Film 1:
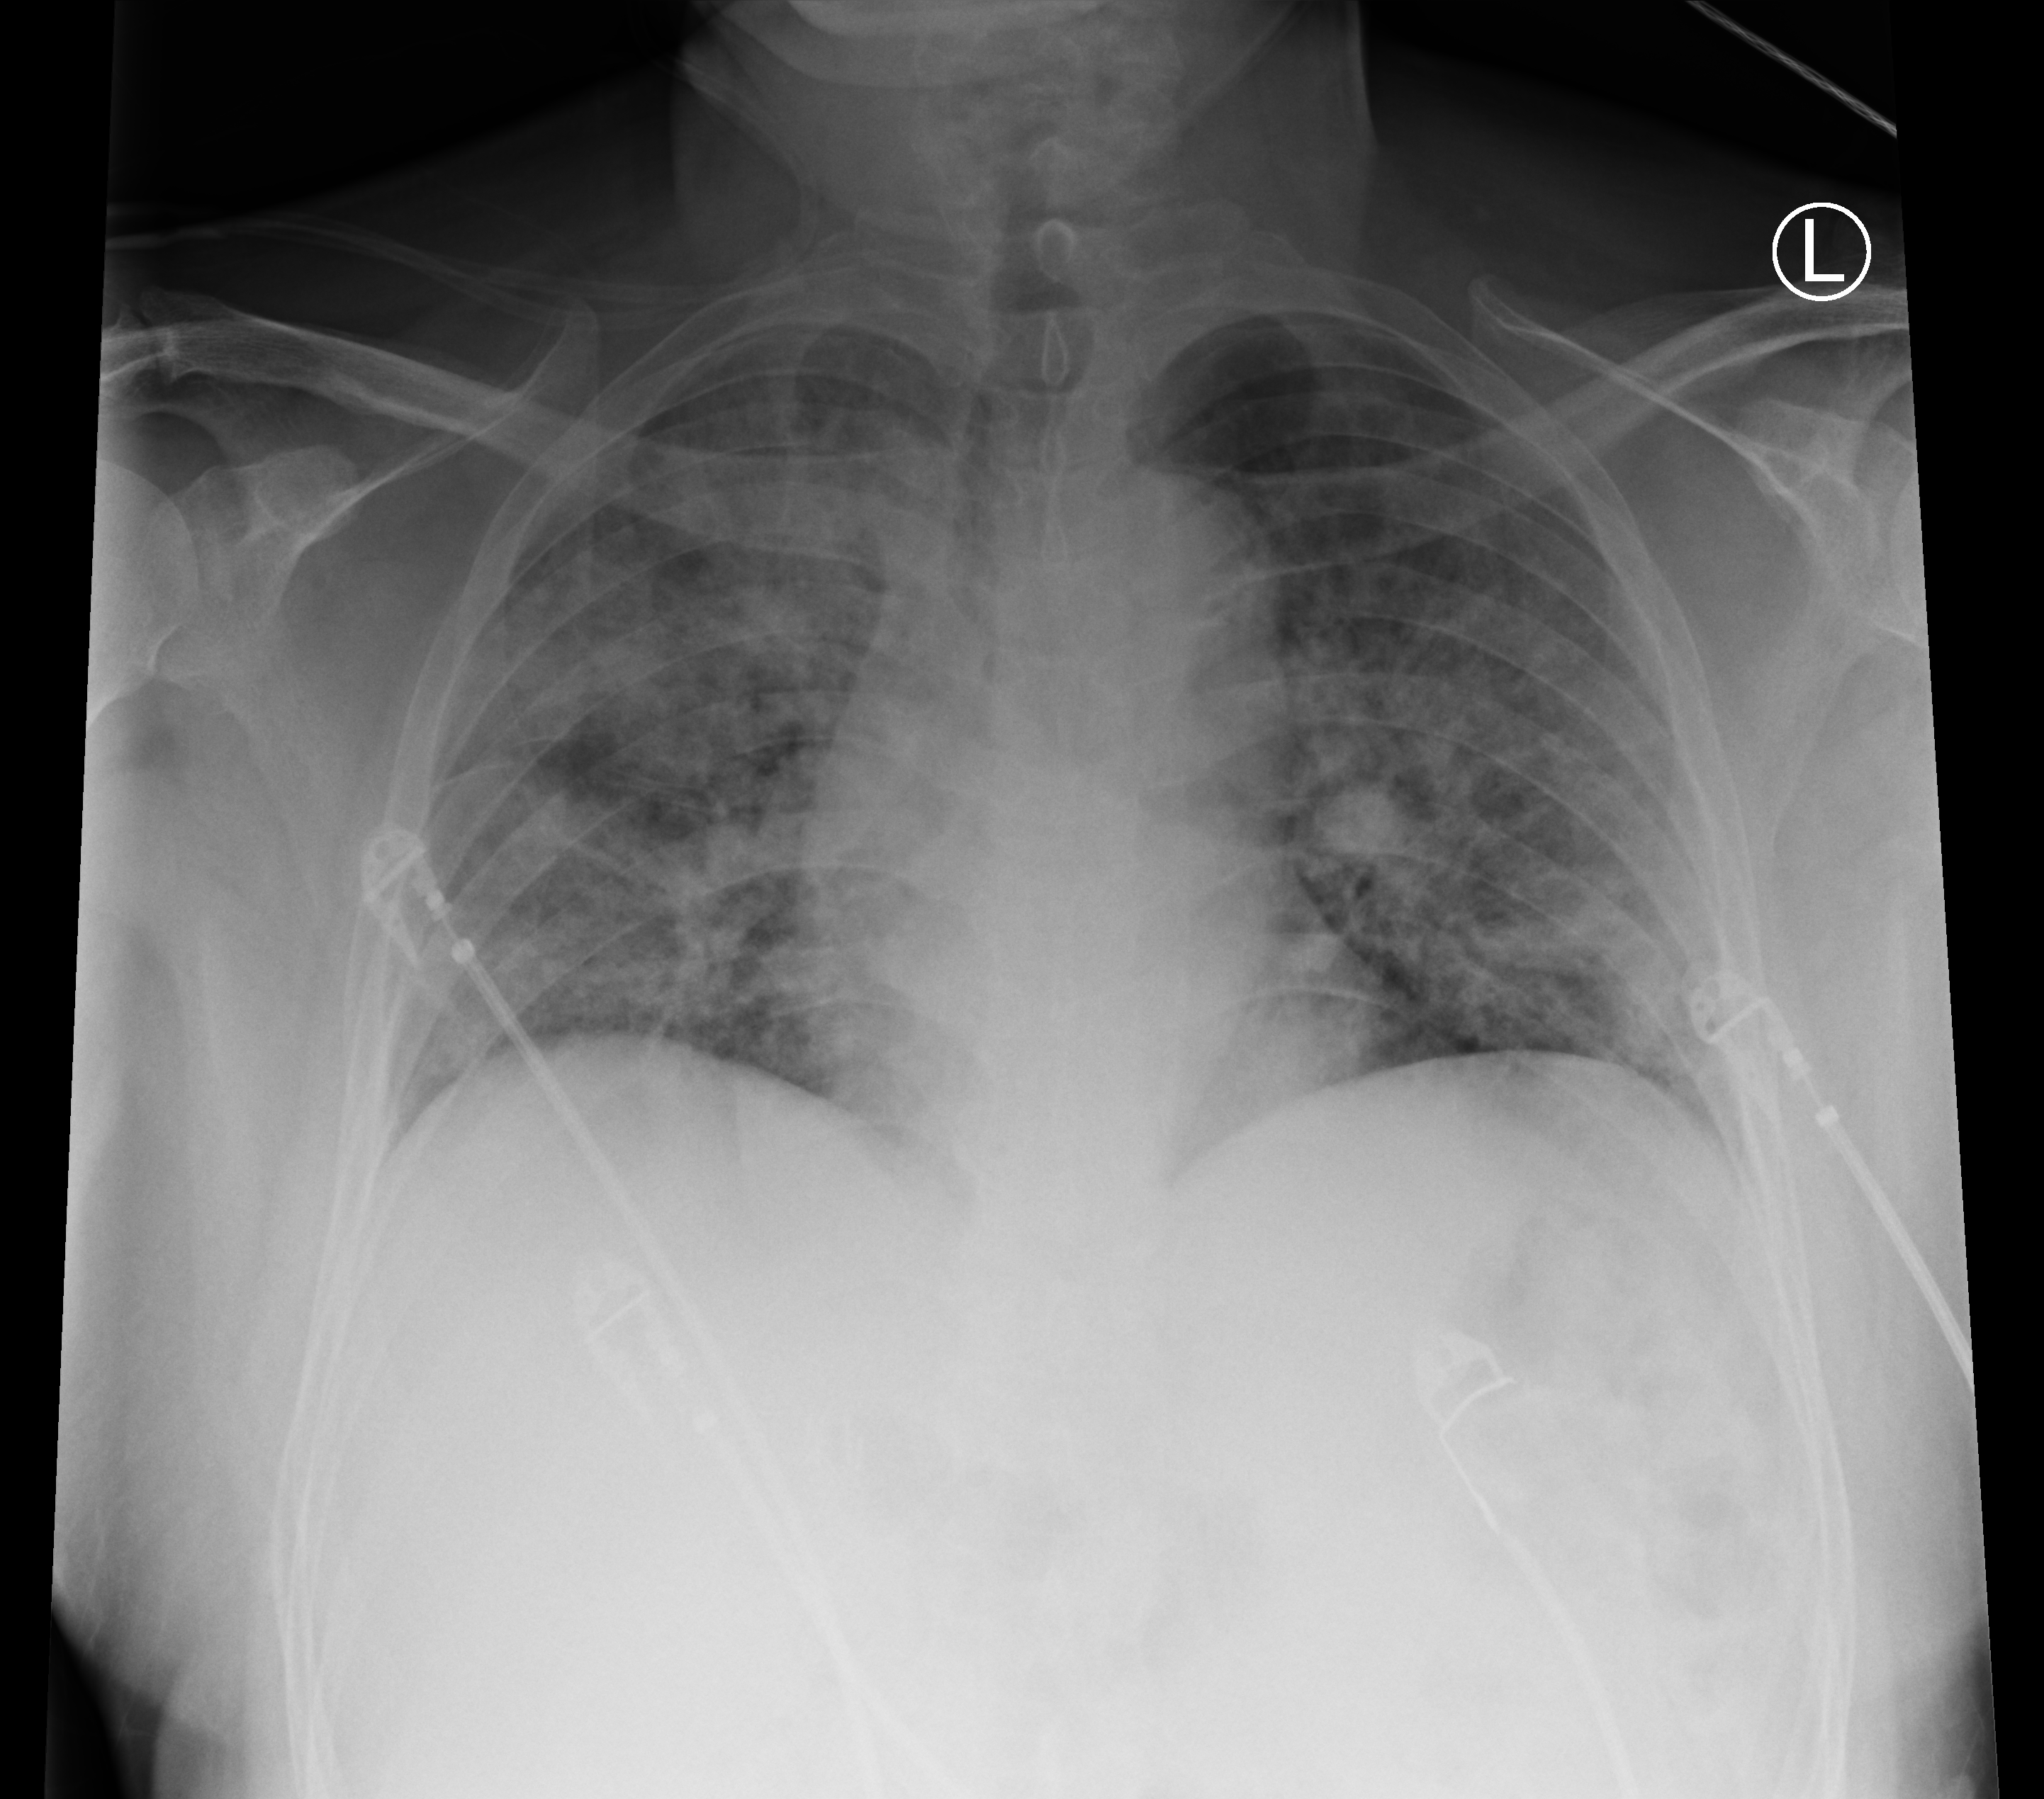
Frontal chest film.
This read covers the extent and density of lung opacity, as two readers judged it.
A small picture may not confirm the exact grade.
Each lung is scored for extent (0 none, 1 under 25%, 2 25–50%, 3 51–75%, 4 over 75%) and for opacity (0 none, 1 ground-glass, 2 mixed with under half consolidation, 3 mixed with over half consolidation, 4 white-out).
{"reads": [{"right_extent": 4, "right_opacity": 2, "left_extent": 3, "left_opacity": 2}, {"right_extent": 4, "right_opacity": 2, "left_extent": 3, "left_opacity": 2}]}
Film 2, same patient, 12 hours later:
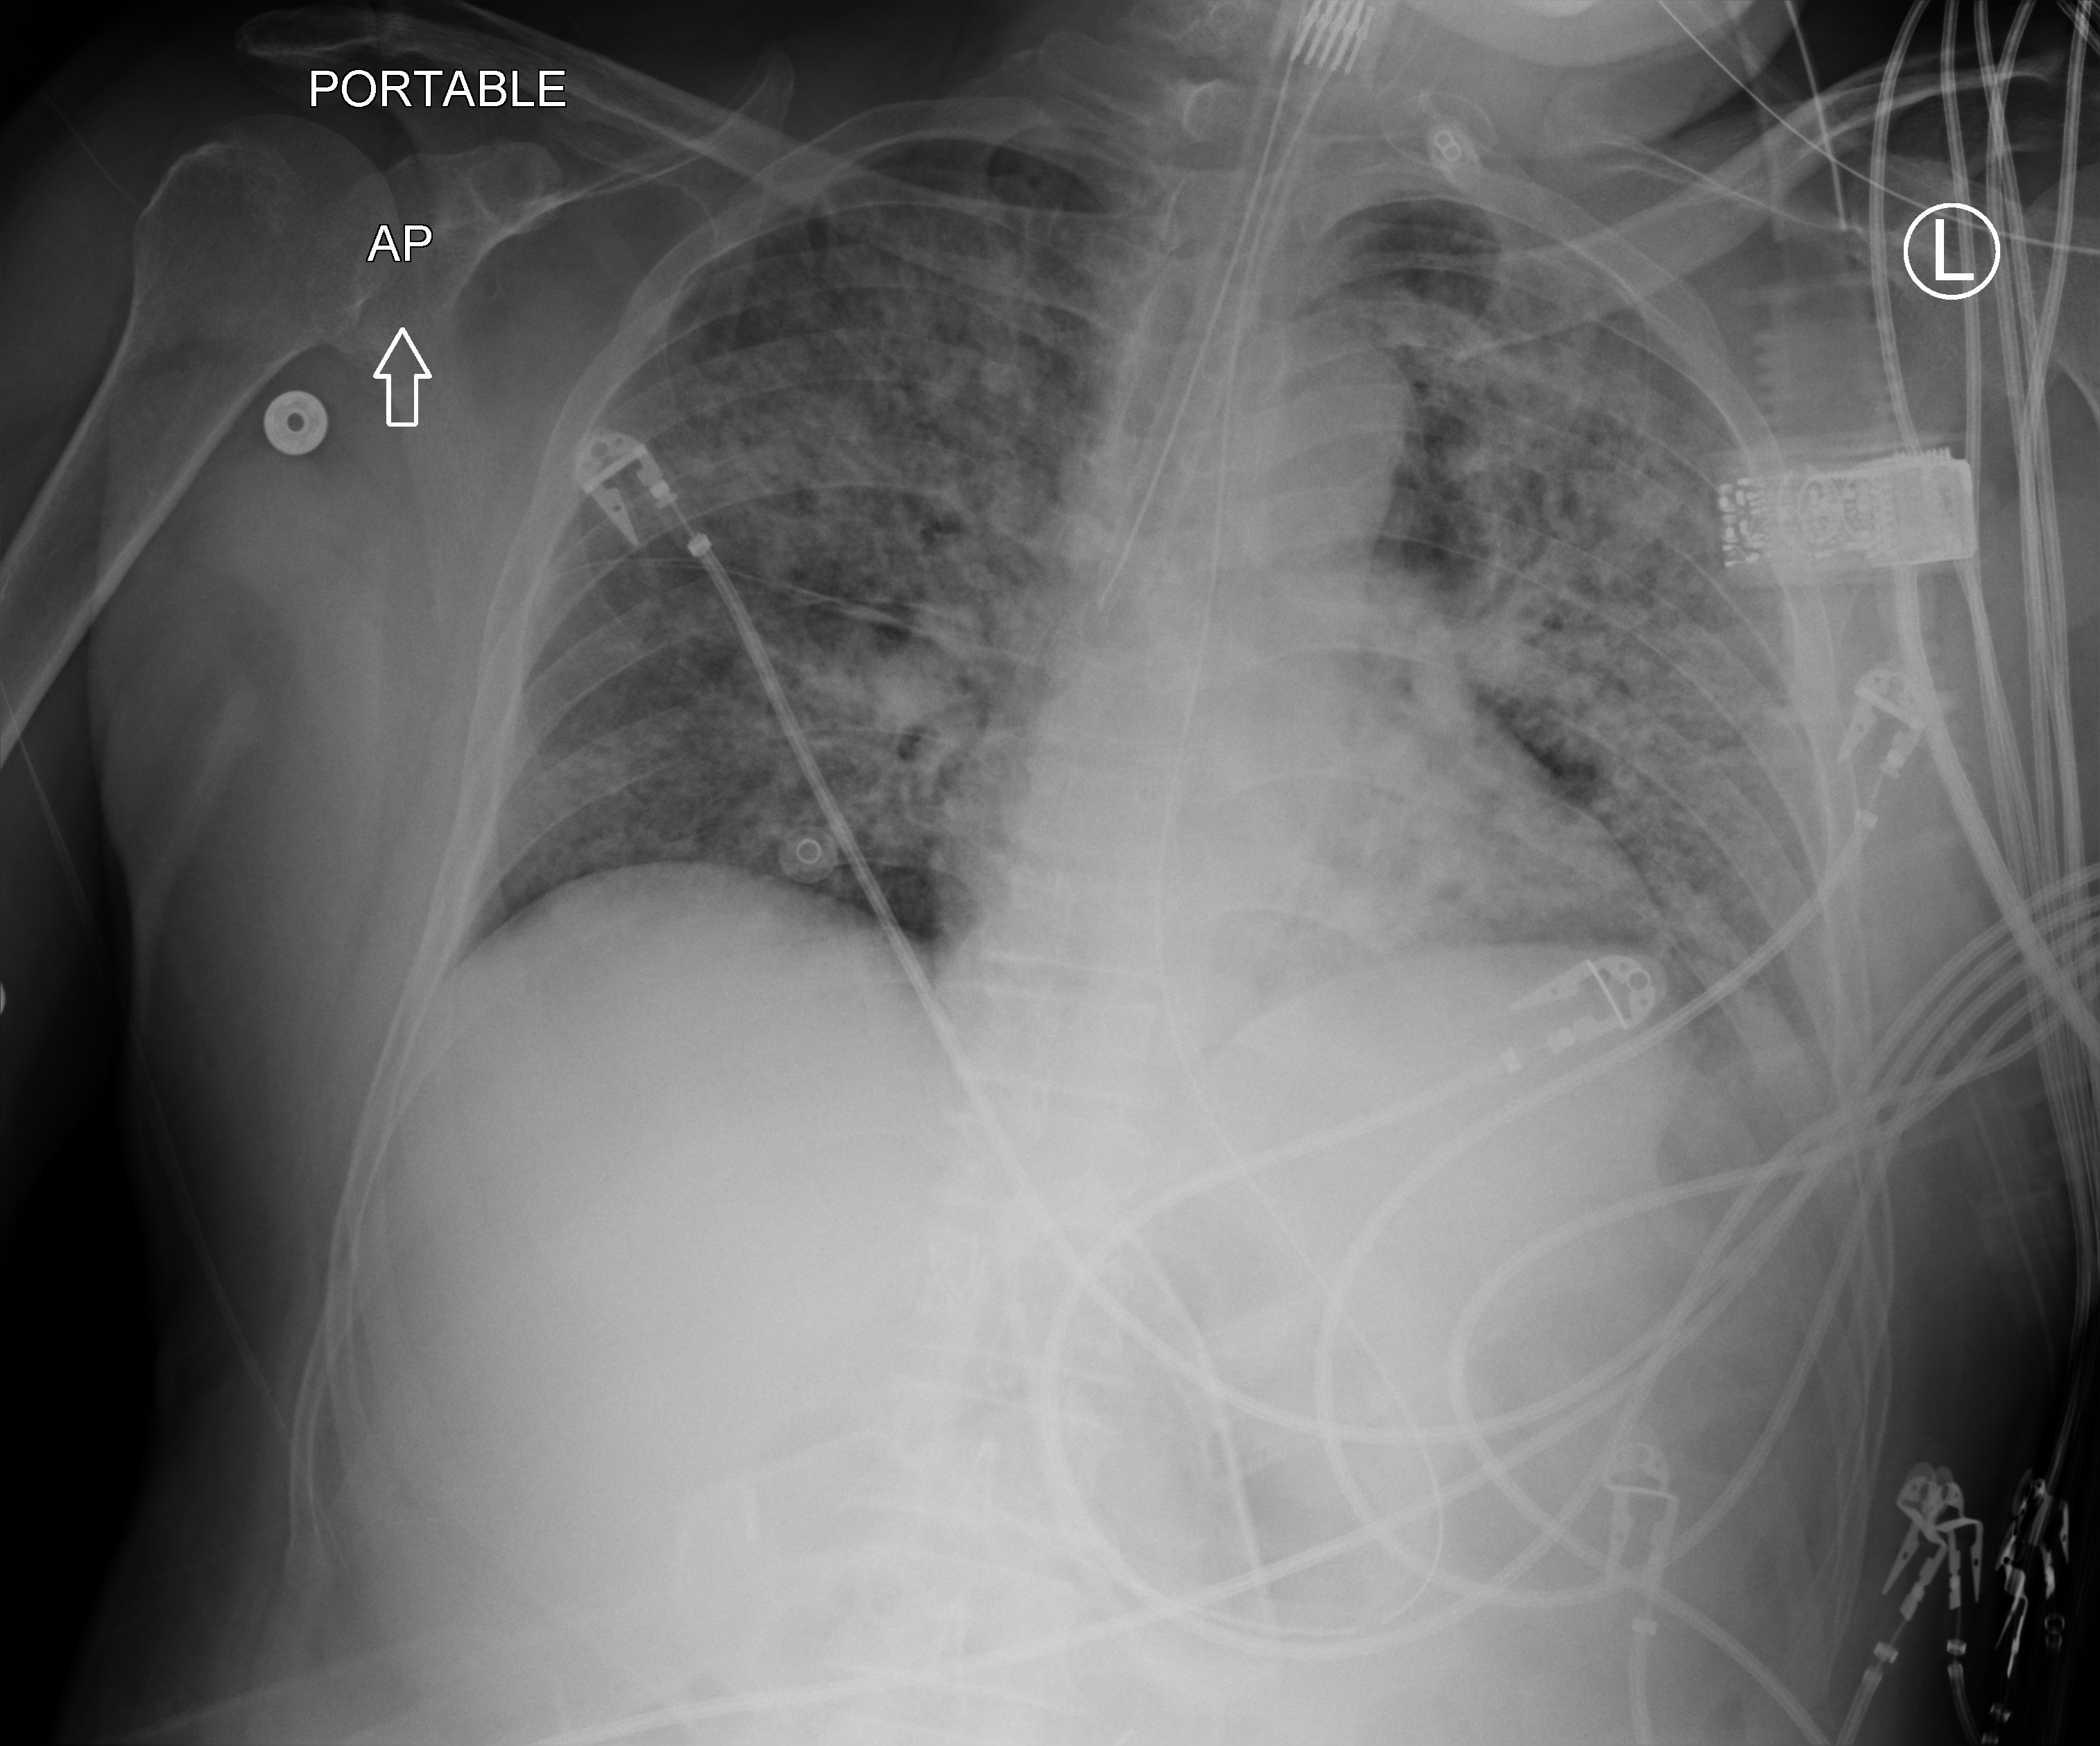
{"reads": [{"right_extent": 4, "right_opacity": 3, "left_extent": 4, "left_opacity": 3}, {"right_extent": 4, "right_opacity": 2, "left_extent": 4, "left_opacity": 2}]}
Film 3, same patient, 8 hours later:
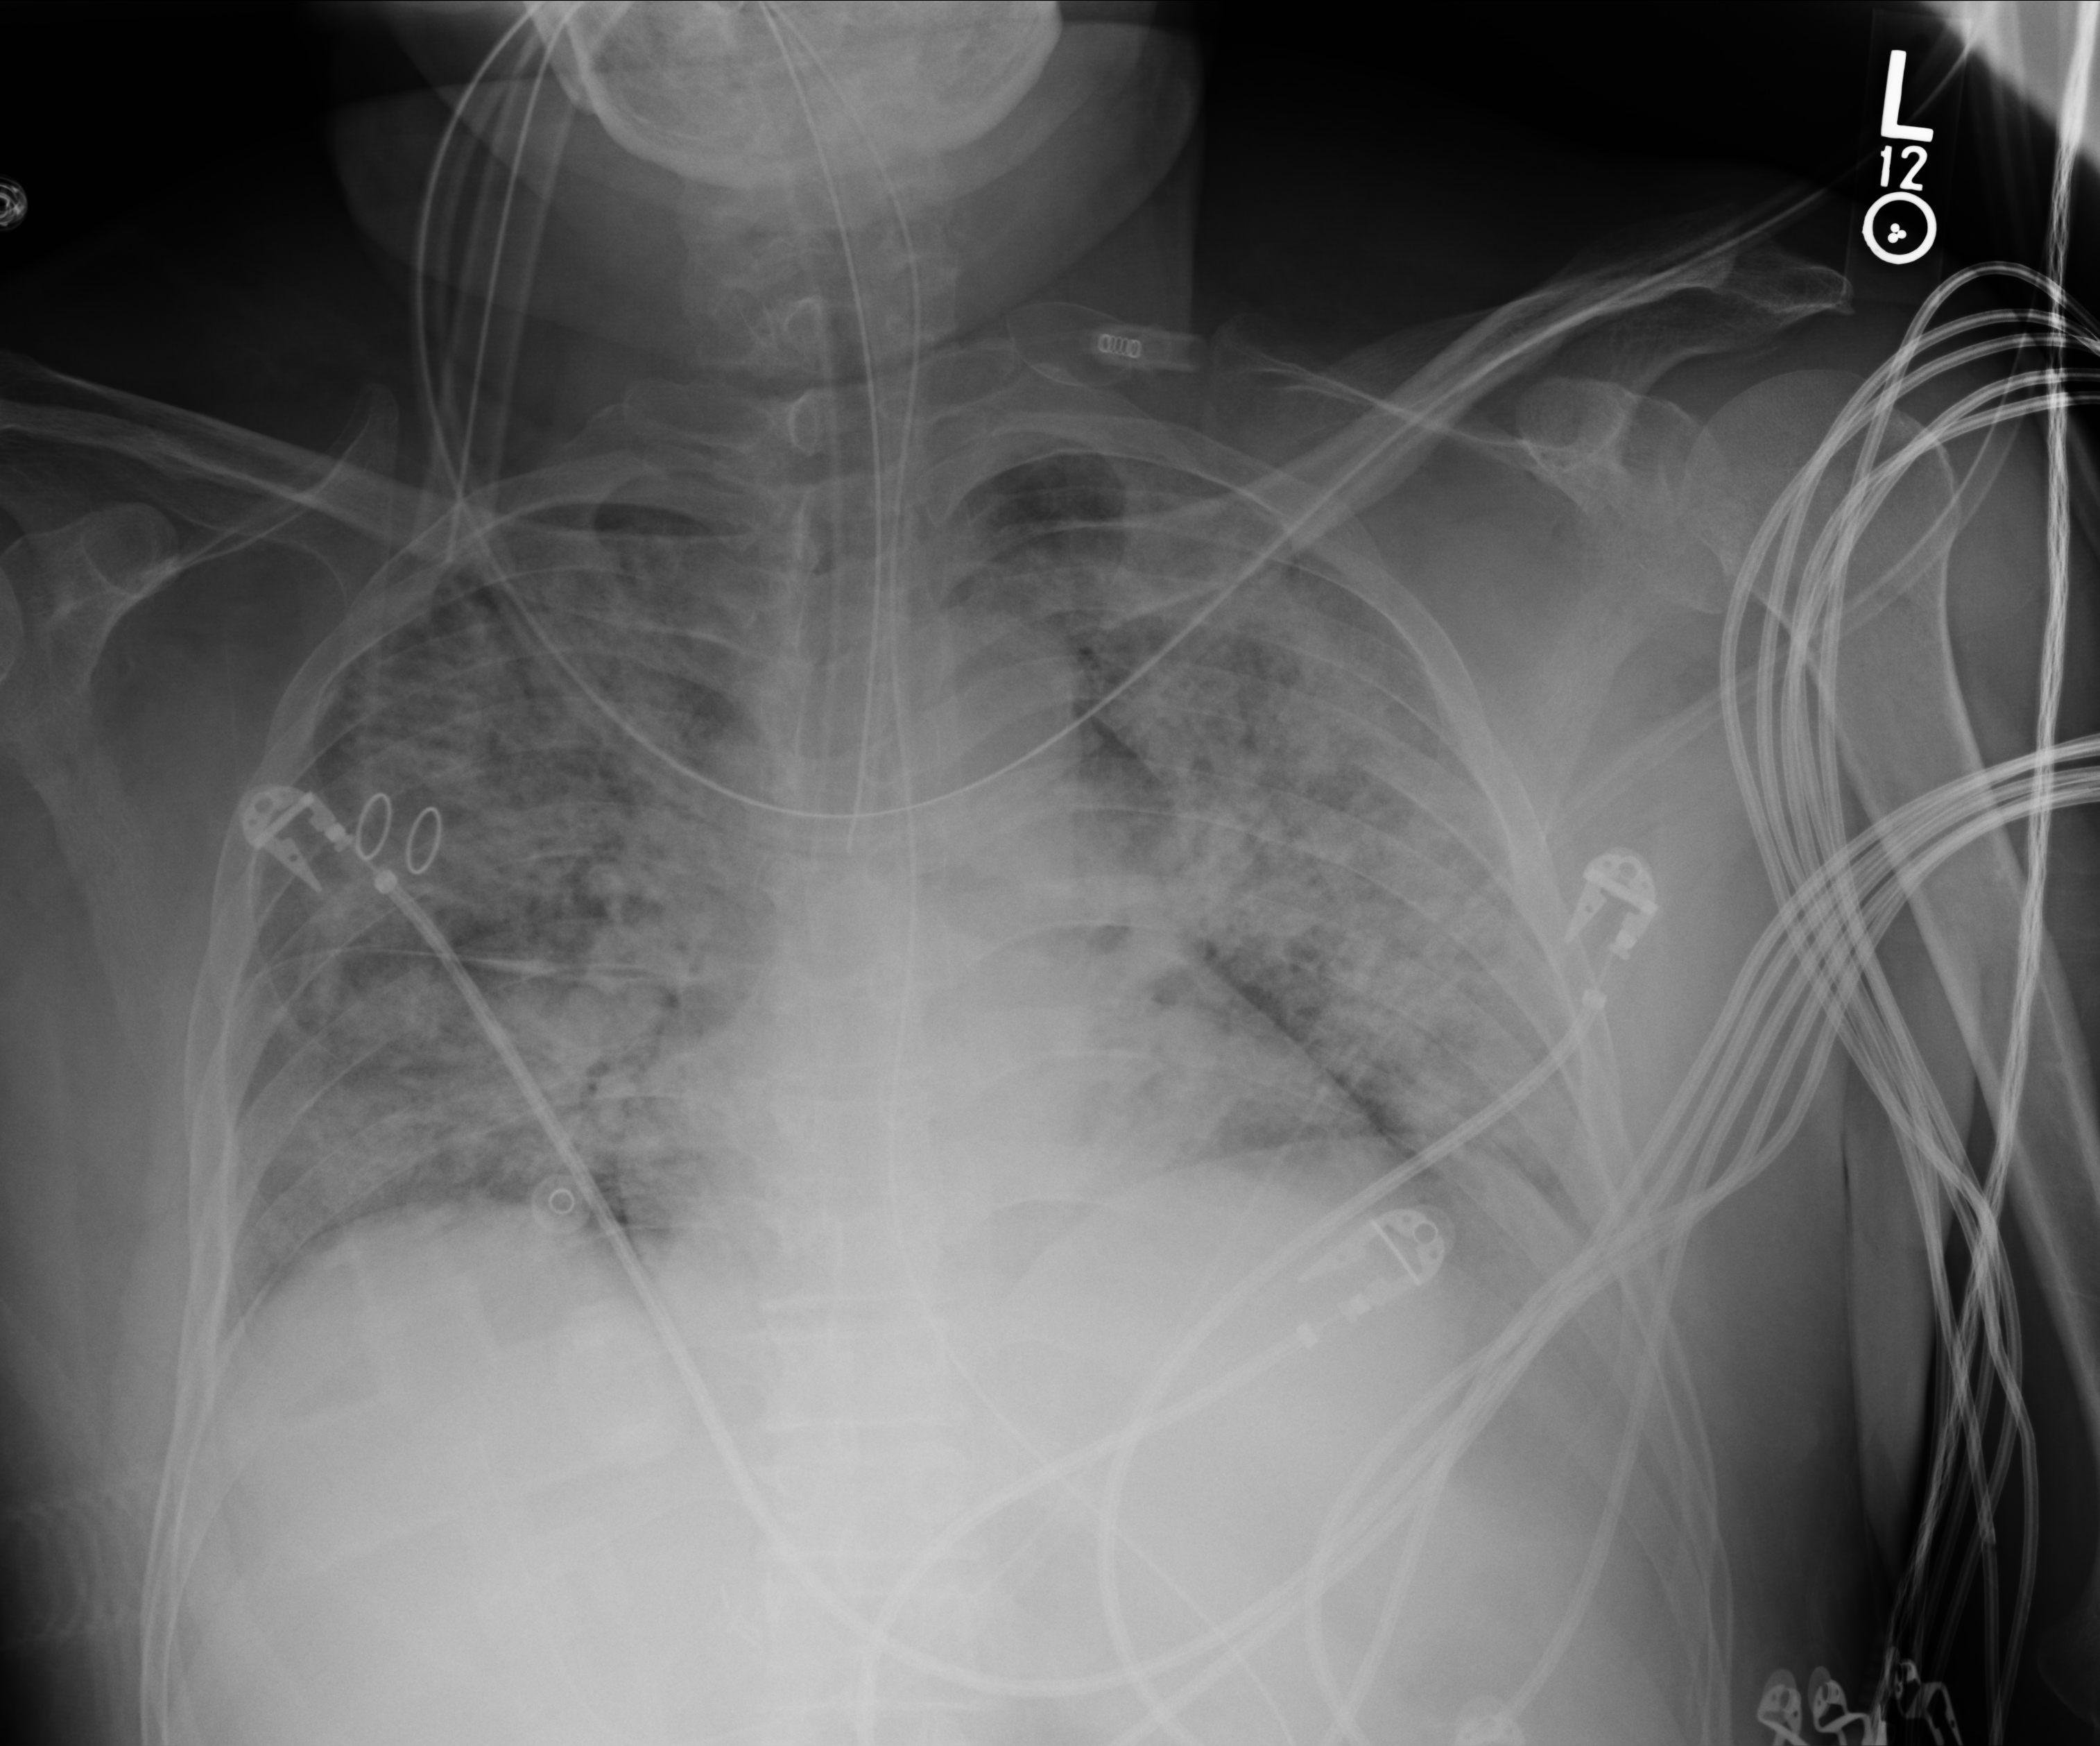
{"reads": [{"right_extent": 4, "right_opacity": 3, "left_extent": 4, "left_opacity": 3}, {"right_extent": 4, "right_opacity": 3, "left_extent": 4, "left_opacity": 3}]}
From the first film to the last, mean total extent rose from 7 to 8 of 8.